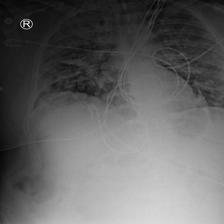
Frontal chest radiograph.
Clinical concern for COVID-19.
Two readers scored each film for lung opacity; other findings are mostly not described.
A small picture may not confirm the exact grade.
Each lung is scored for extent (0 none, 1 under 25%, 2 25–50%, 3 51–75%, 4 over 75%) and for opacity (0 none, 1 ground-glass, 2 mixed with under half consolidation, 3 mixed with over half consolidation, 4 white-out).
{"reads": [{"right_extent": 4, "right_opacity": 3, "left_extent": 4, "left_opacity": 2}, {"right_extent": 4, "right_opacity": 3, "left_extent": 4, "left_opacity": 2}]}